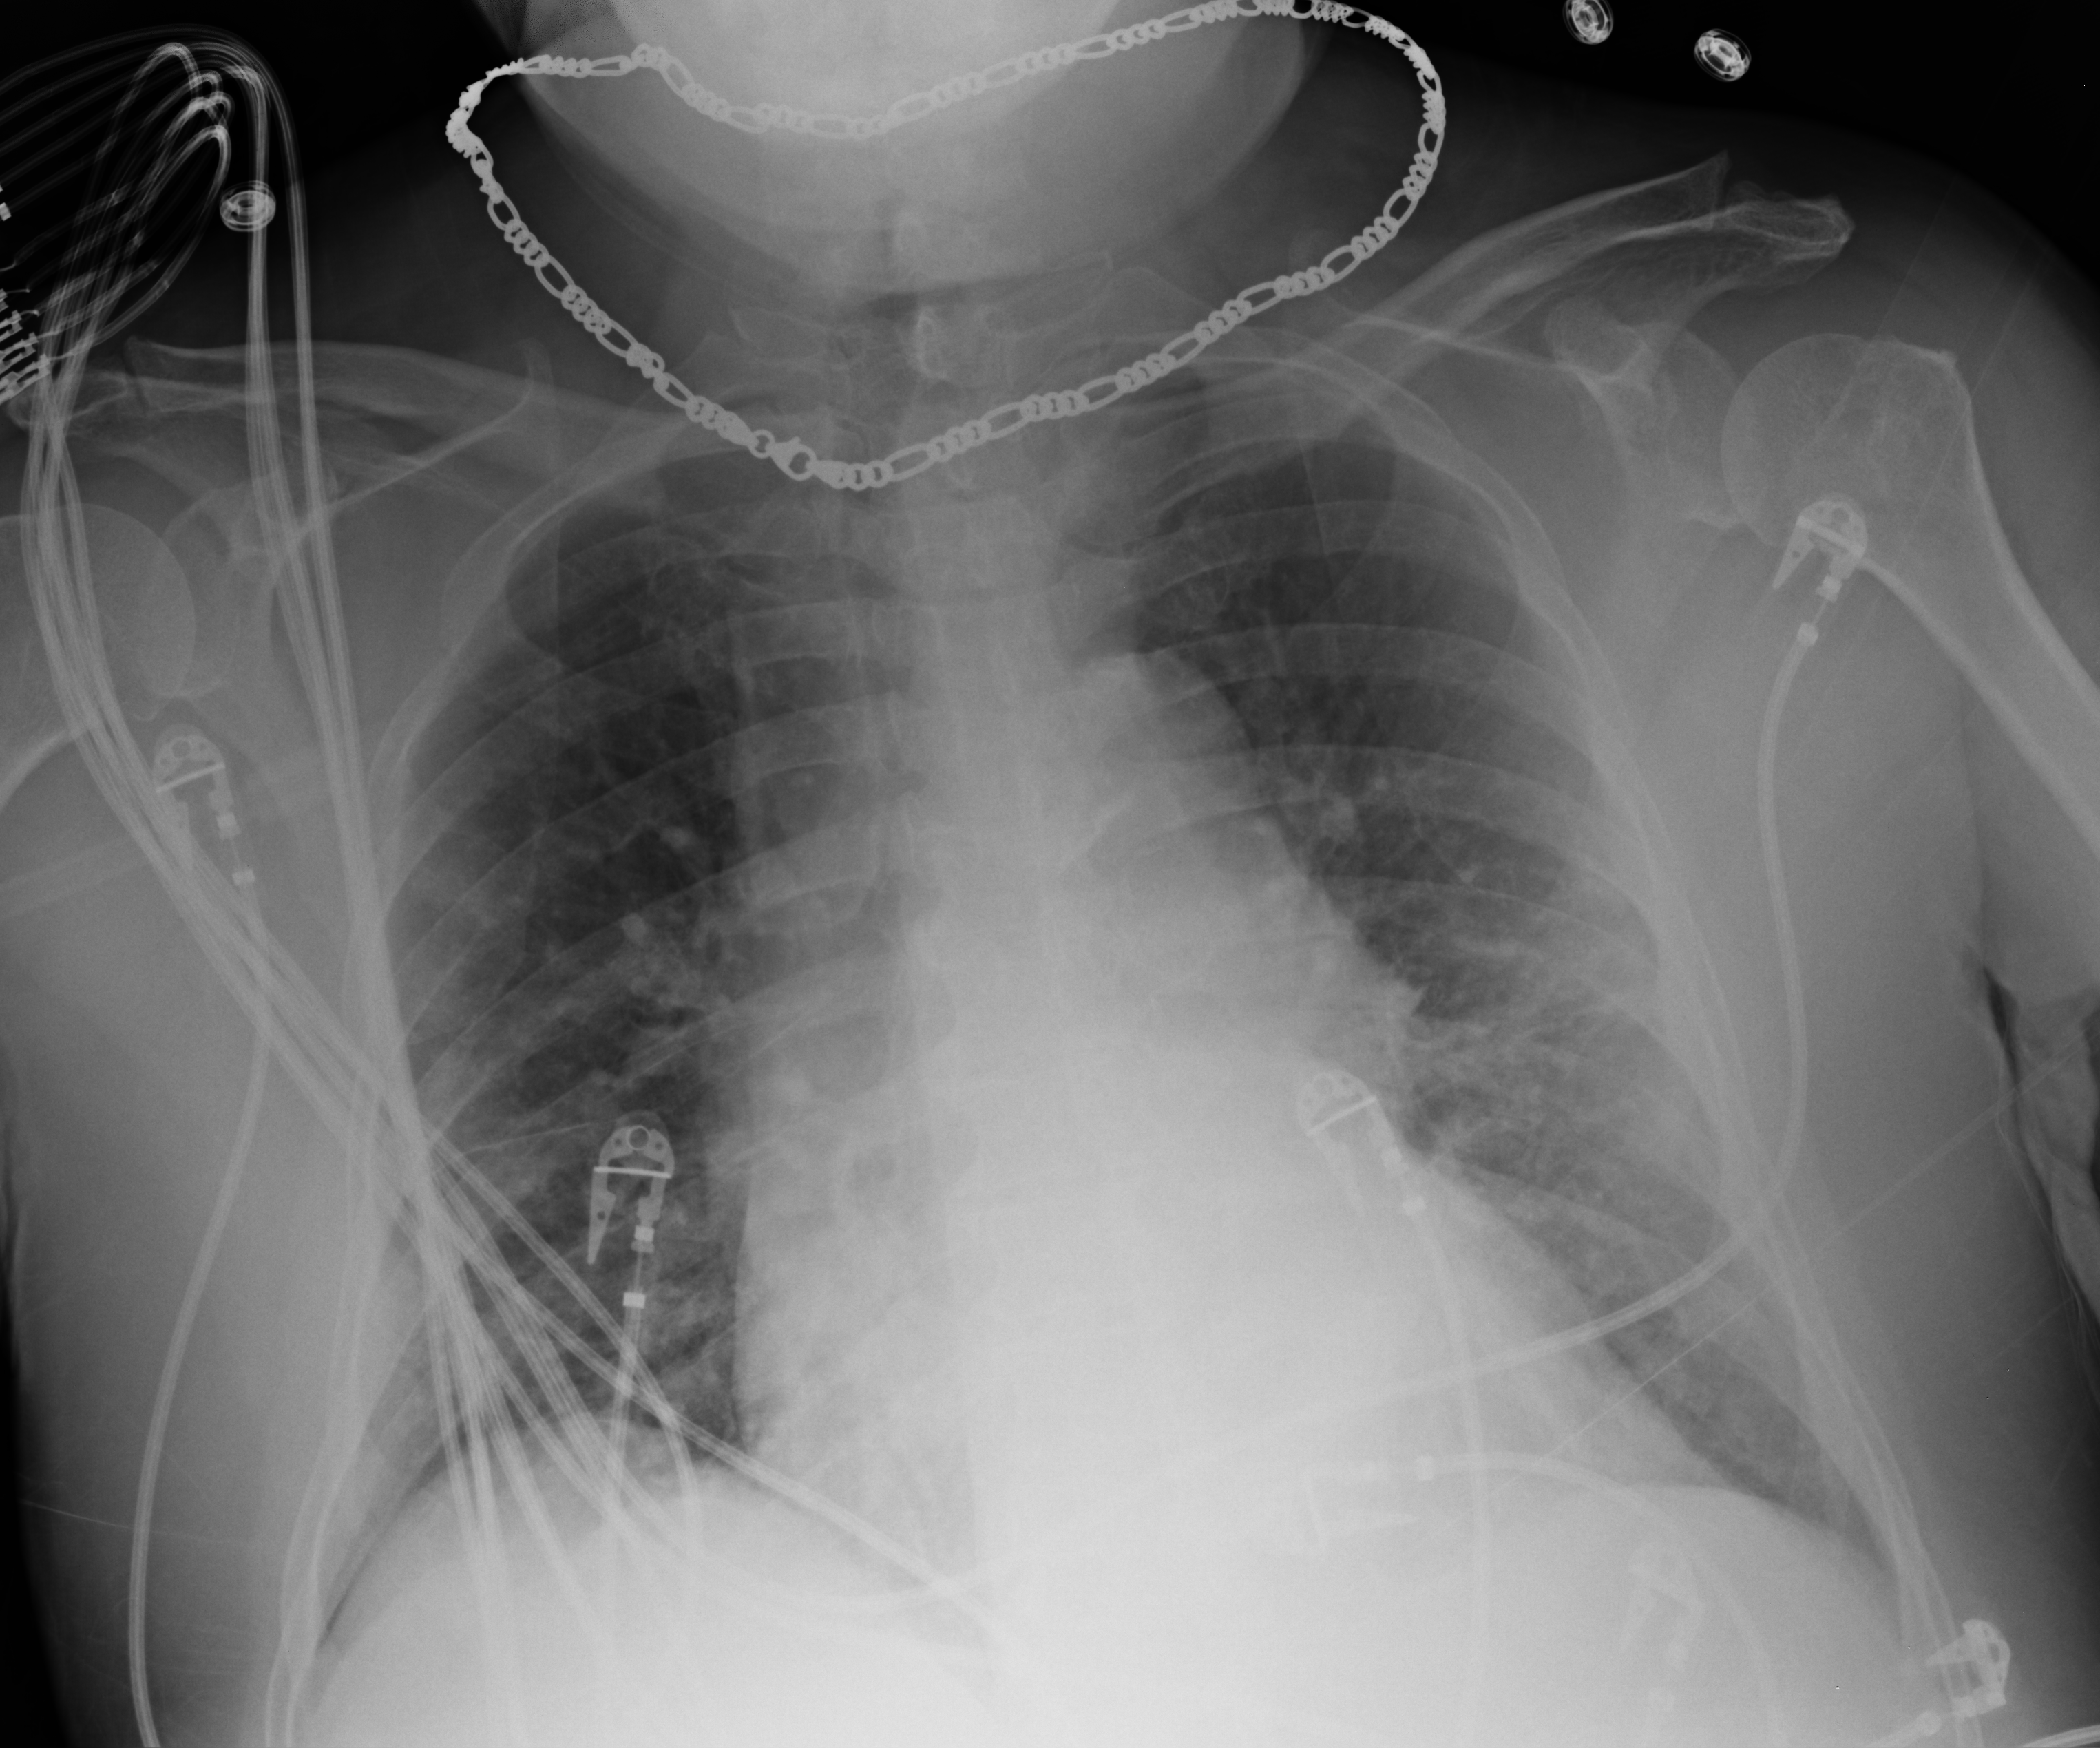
Frontal chest film.
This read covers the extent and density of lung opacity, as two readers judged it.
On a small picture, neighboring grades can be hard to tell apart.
Right lung: mixed opacity, mostly ground-glass, involving 25–50%. Left lung: one reader saw mixed opacity, mostly consolidation, involving 25–50%; the other saw mixed opacity, mostly ground-glass, involving 25–50%.